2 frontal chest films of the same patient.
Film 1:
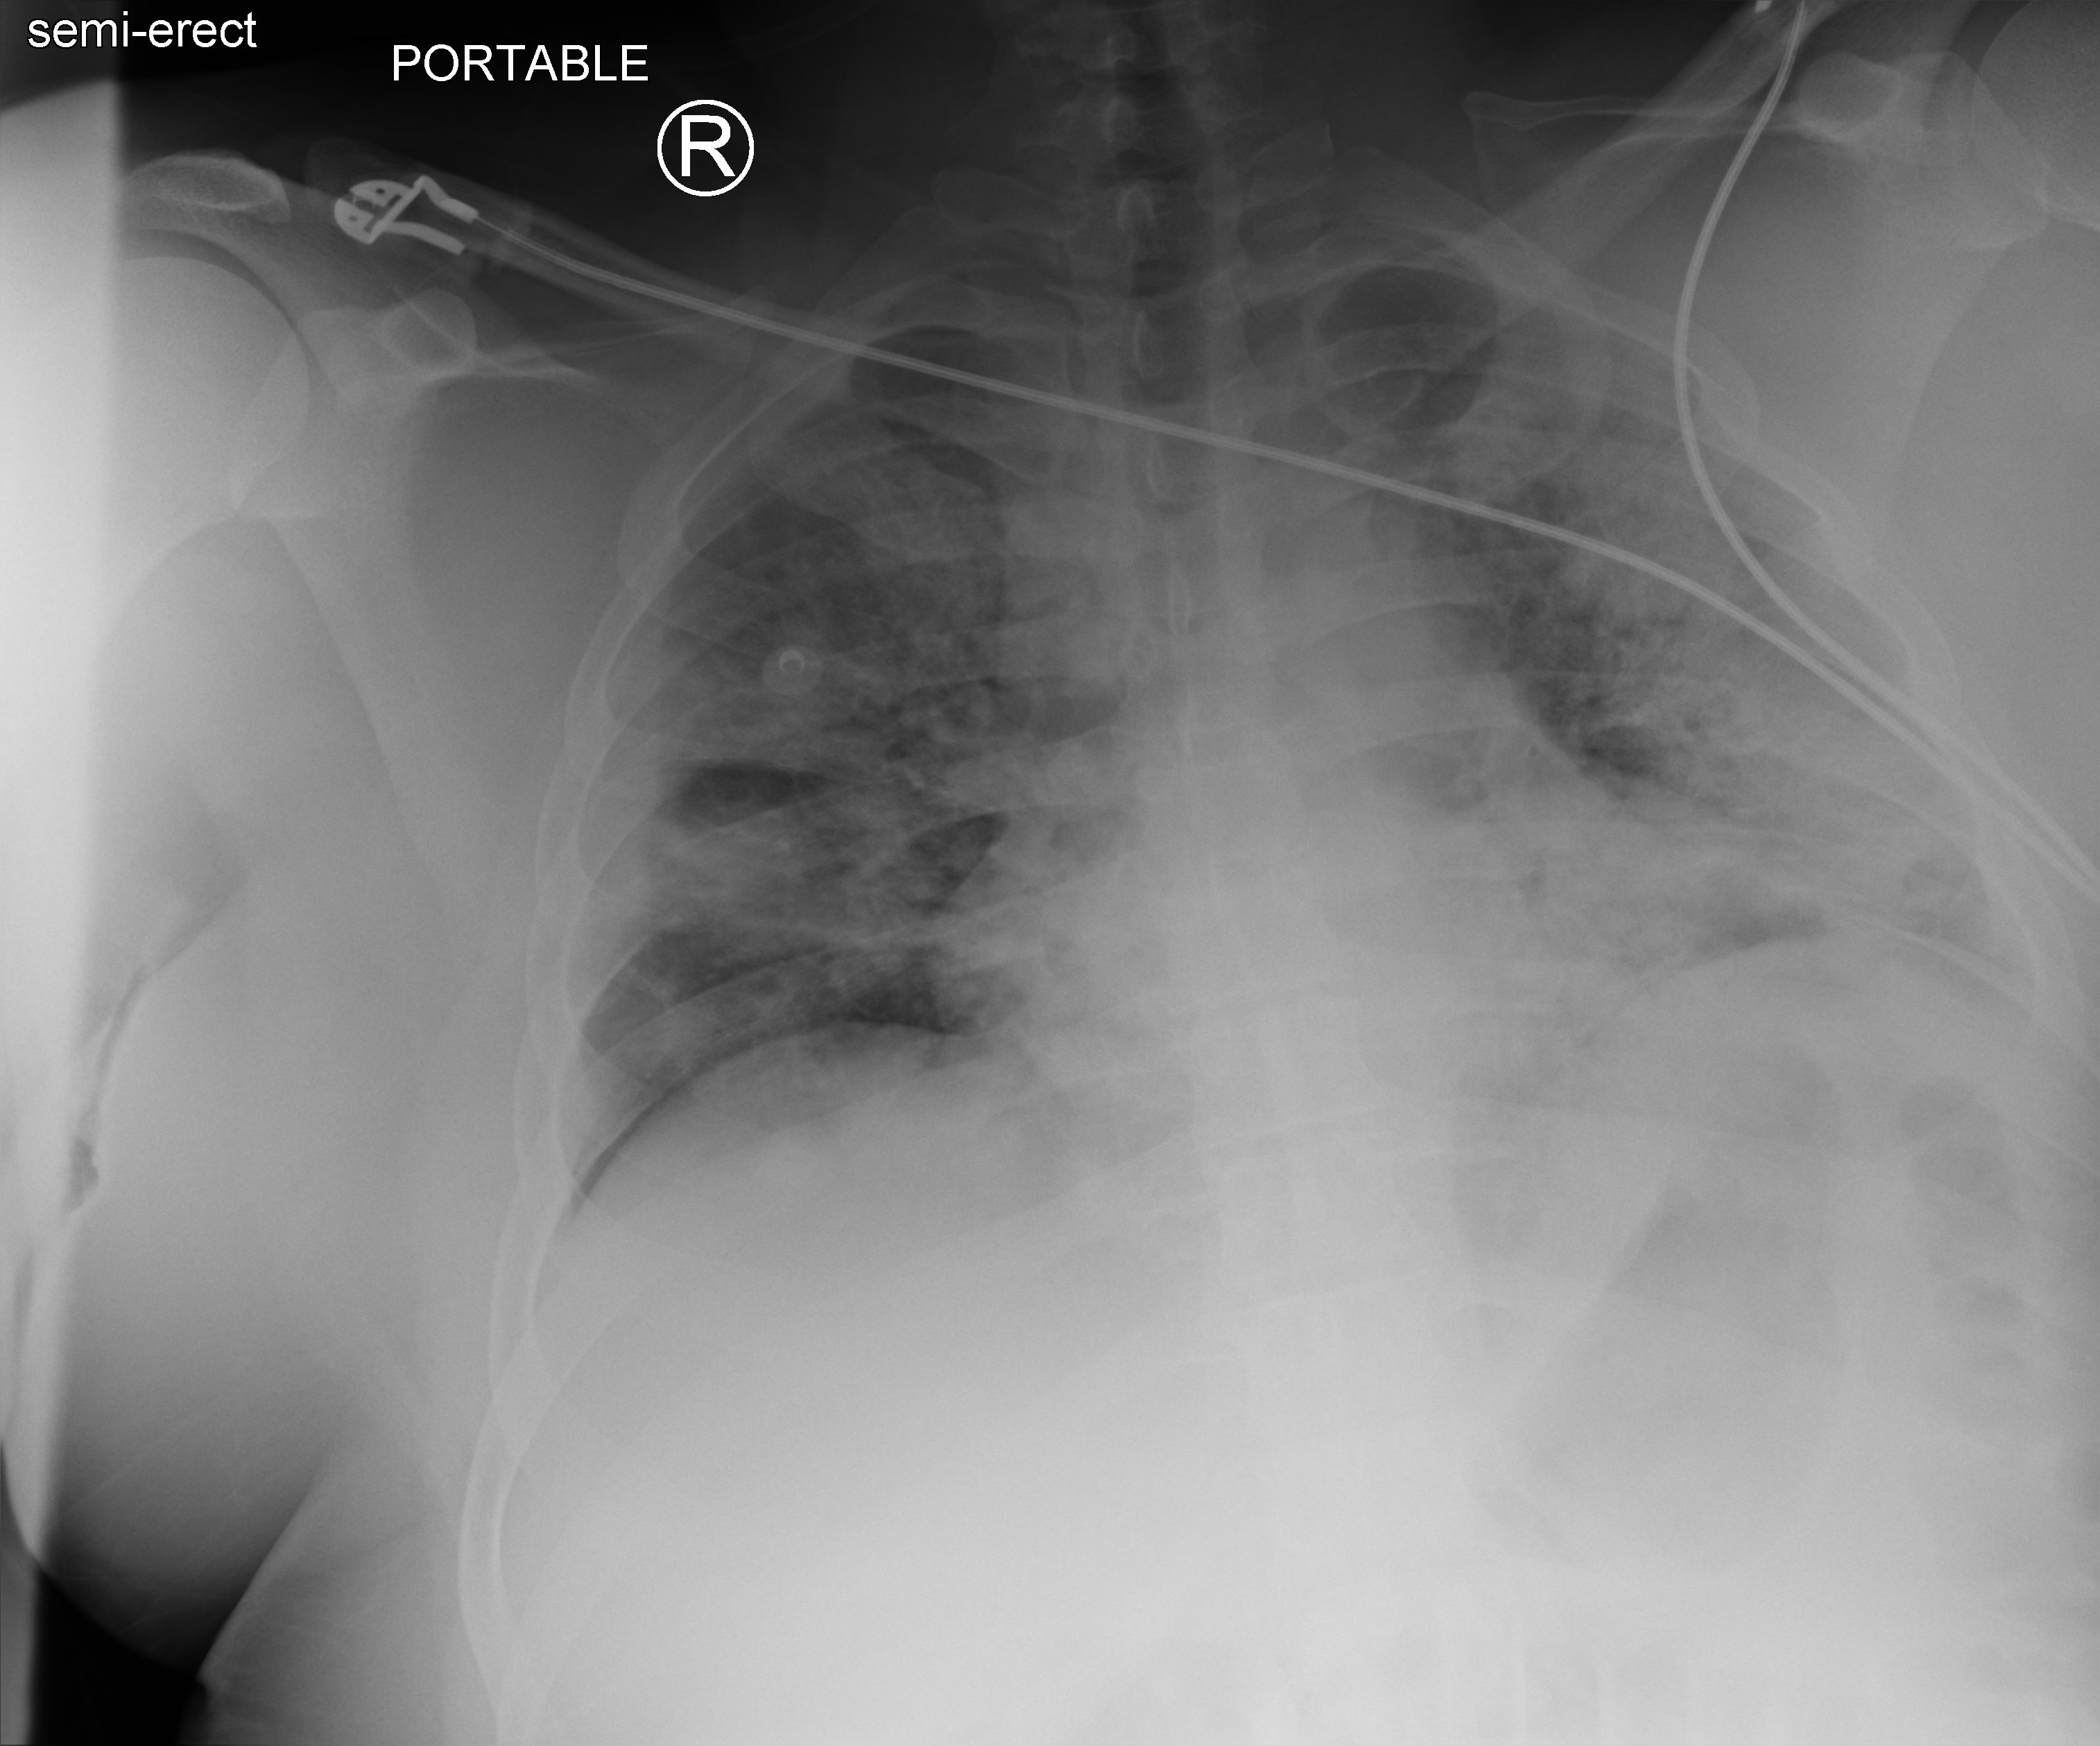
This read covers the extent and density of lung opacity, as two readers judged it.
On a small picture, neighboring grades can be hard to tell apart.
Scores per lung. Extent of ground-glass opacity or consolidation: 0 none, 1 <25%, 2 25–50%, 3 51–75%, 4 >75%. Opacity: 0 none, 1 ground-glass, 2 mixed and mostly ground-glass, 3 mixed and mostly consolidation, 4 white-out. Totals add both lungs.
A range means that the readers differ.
Right lung extent 4, opacity 3; left lung extent 4, opacity 3. Mean totals: extent 8 of 8, opacity 6 of 8.
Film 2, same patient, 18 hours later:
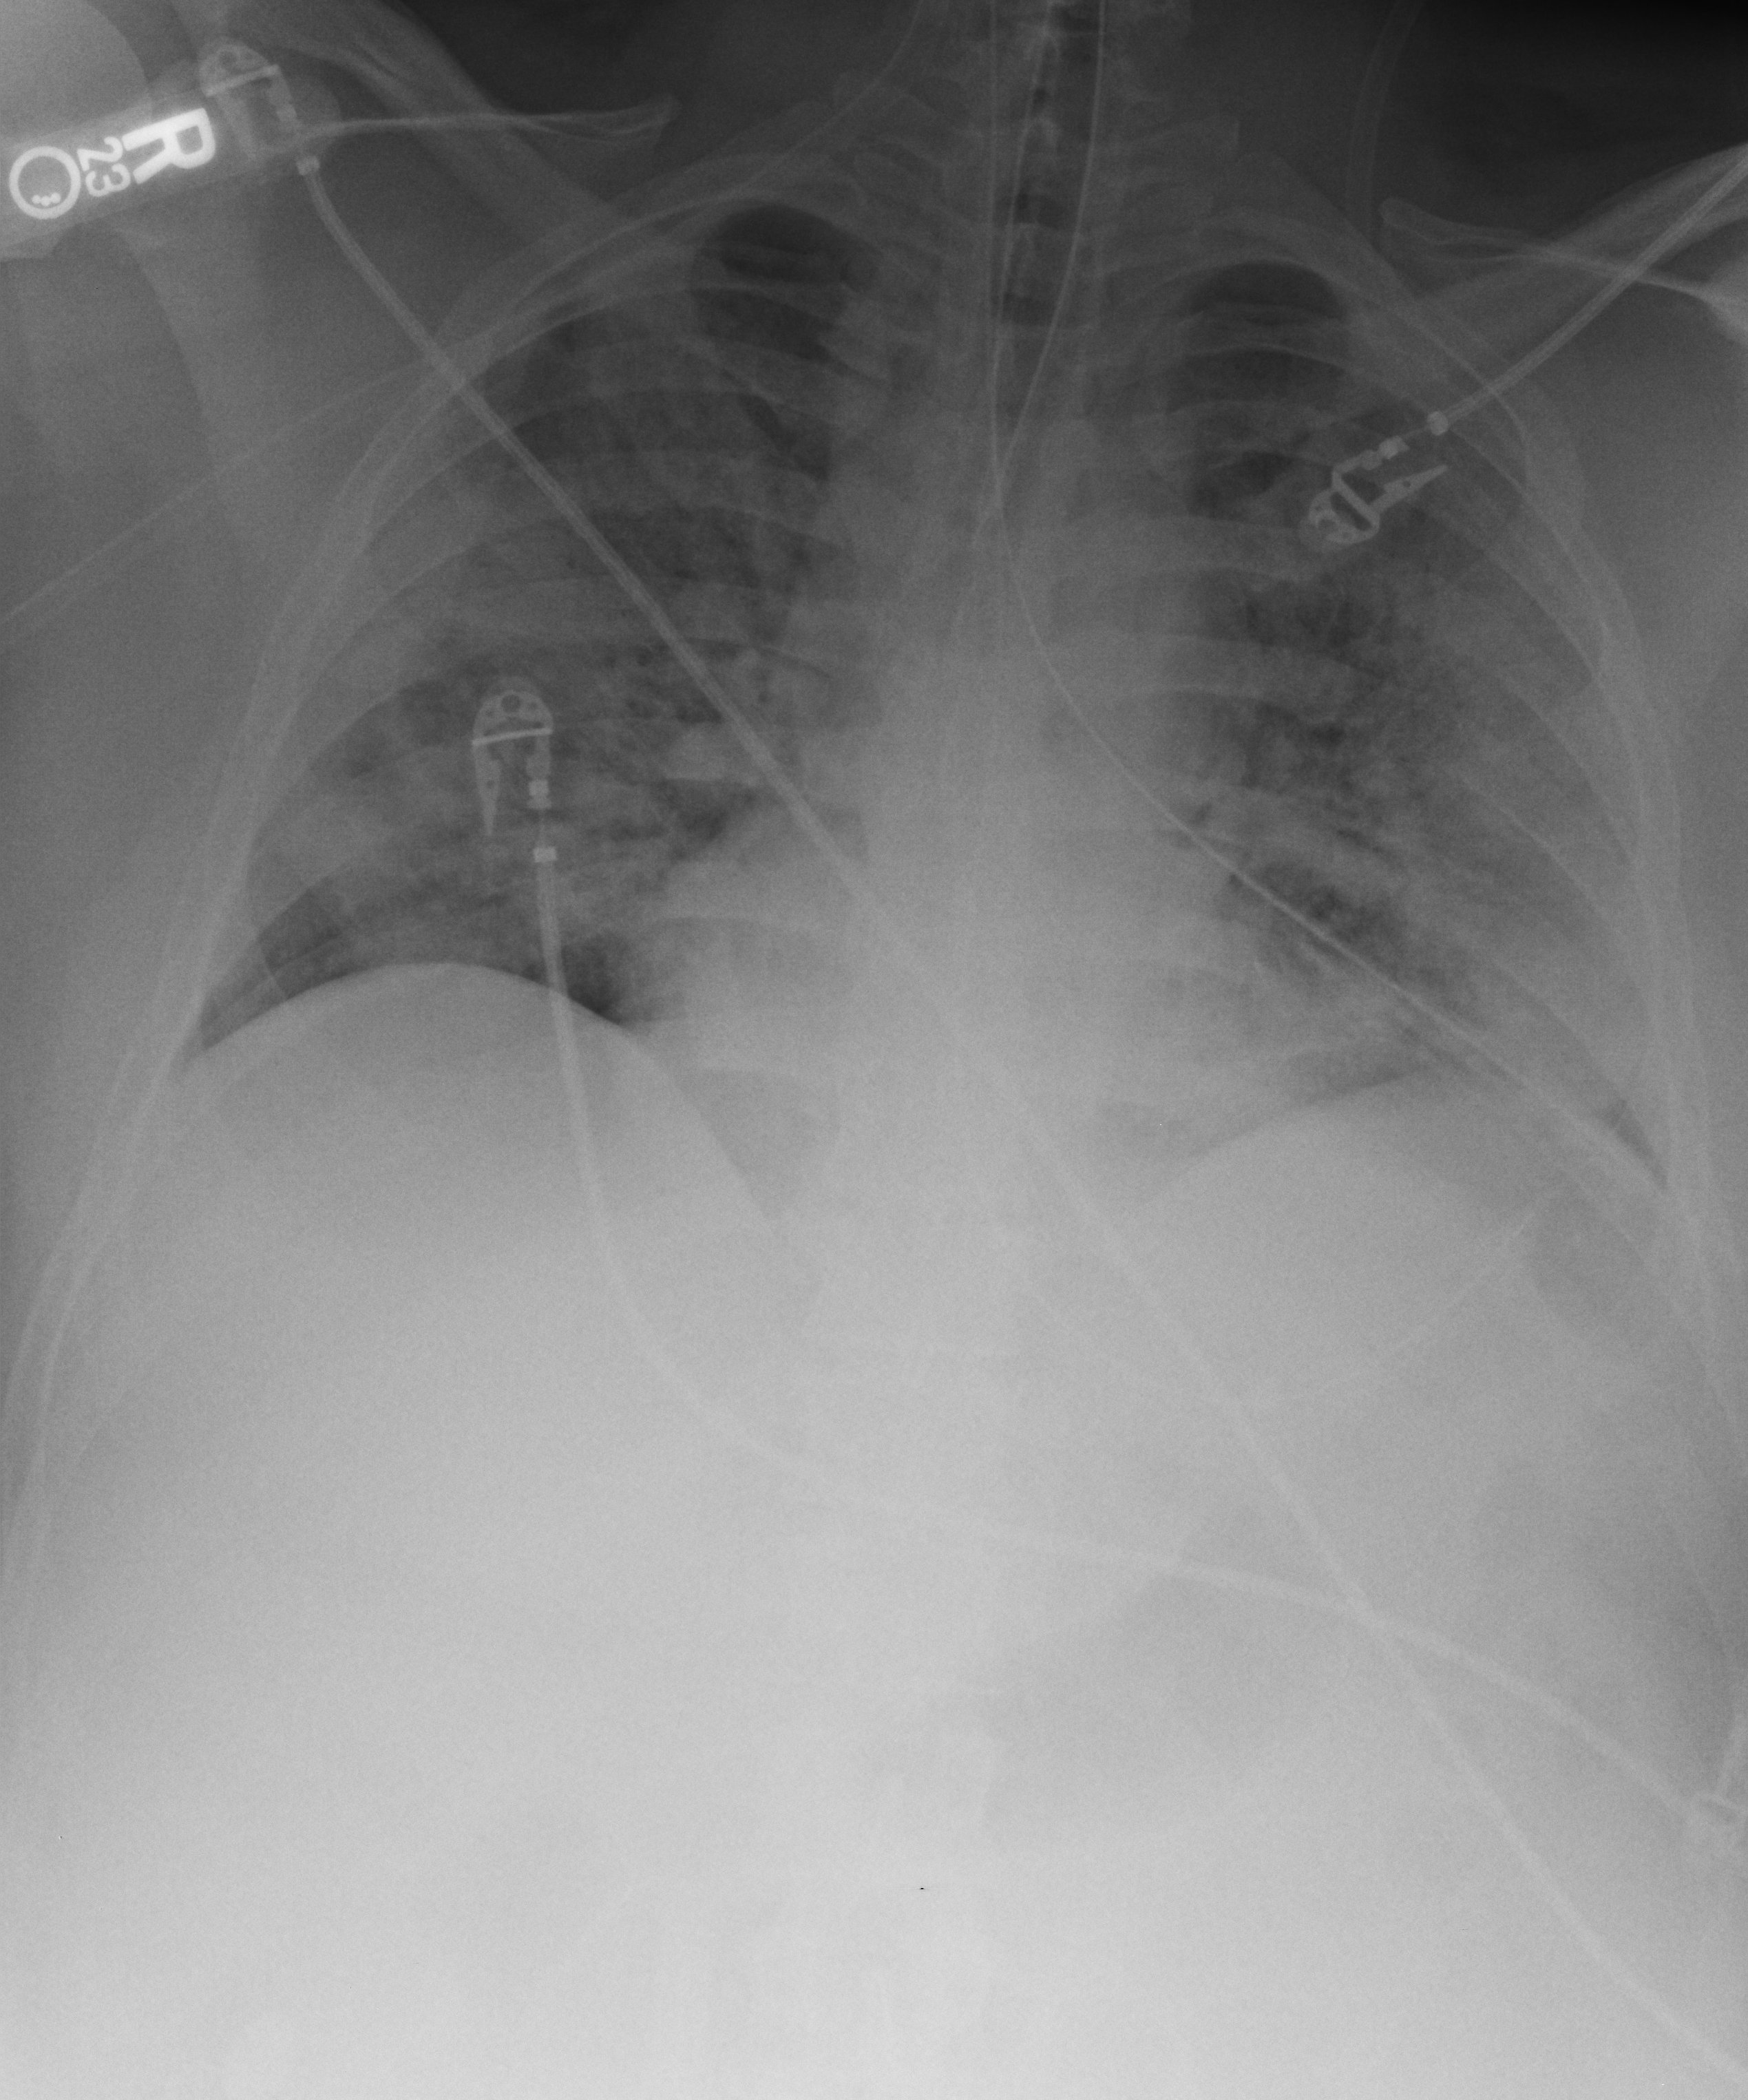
Right lung extent 4, opacity 3; left lung extent 4, opacity 3. Mean totals: extent 8 of 8, opacity 6 of 8.
Mean total extent is 8 of 8 on both the first and the last film.